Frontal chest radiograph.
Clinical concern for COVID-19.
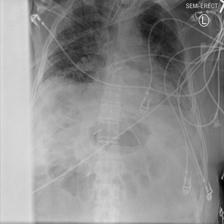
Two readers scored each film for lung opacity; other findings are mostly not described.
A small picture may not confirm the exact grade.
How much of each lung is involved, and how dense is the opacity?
Right lung: one reader saw mixed opacity, mostly ground-glass, involving over 75%; the other saw mixed opacity, mostly ground-glass, involving 25–50%. Left lung: one reader saw mixed opacity, mostly ground-glass, involving 25–50%; the other saw mixed opacity, mostly consolidation, involving 25–50%.